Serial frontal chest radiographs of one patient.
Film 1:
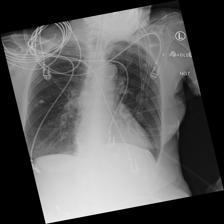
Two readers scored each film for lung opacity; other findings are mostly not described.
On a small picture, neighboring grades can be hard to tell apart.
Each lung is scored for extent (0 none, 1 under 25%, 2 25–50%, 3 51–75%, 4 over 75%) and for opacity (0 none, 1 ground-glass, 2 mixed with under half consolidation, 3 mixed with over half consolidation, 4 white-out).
Reader 1: extent right 0, left 0 (total 0); opacity right 0, left 0 (total 0).
Reader 2: extent right 1, left 1 (total 2); opacity right 1, left 1 (total 2).
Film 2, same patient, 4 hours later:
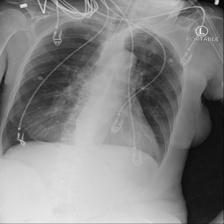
Reader 1: extent right 0, left 0 (total 0); opacity right 0, left 0 (total 0).
Reader 2: extent right 1, left 1 (total 2); opacity right 1, left 1 (total 2).
The first and last films have the same mean total extent, 1 of 8.